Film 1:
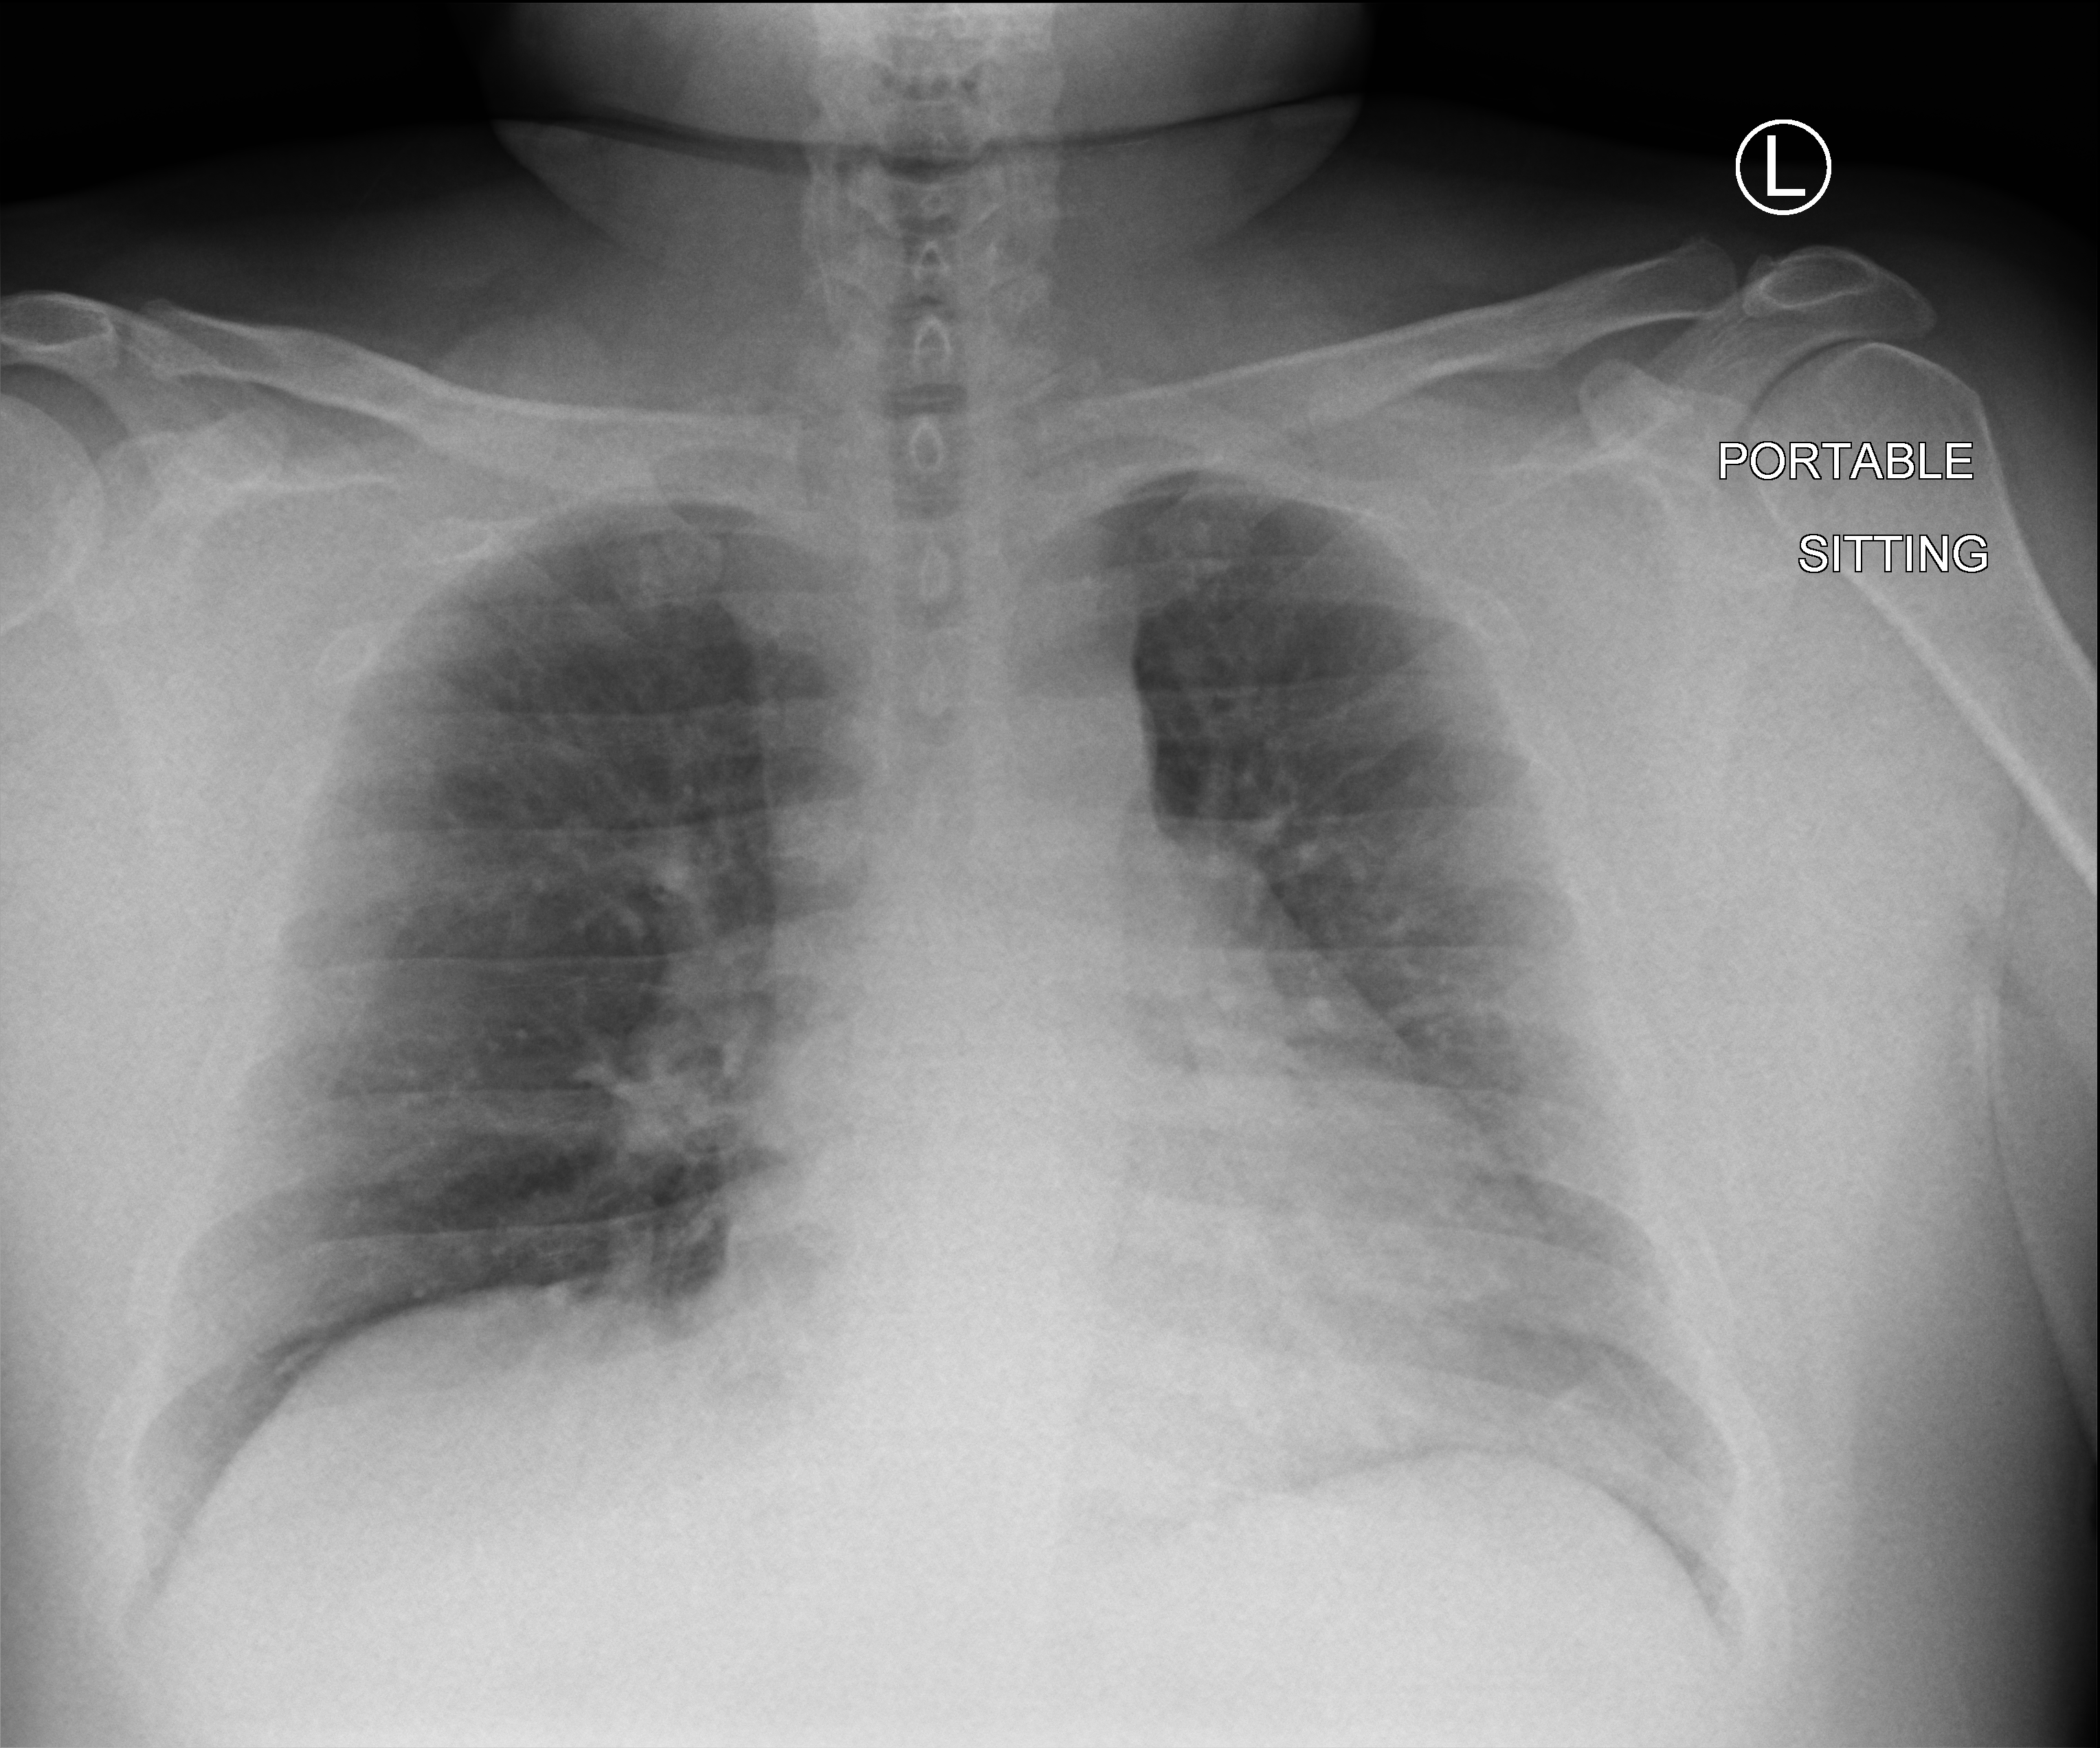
Frontal chest film.
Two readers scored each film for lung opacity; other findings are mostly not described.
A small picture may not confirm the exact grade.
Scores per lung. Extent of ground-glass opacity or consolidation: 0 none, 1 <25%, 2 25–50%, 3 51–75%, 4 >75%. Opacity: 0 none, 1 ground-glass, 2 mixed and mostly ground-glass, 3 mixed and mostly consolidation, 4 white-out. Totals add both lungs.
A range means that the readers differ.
Right lung extent 0, opacity 0; left lung extent 0, opacity 0. Mean totals: extent 0 of 8, opacity 0 of 8.
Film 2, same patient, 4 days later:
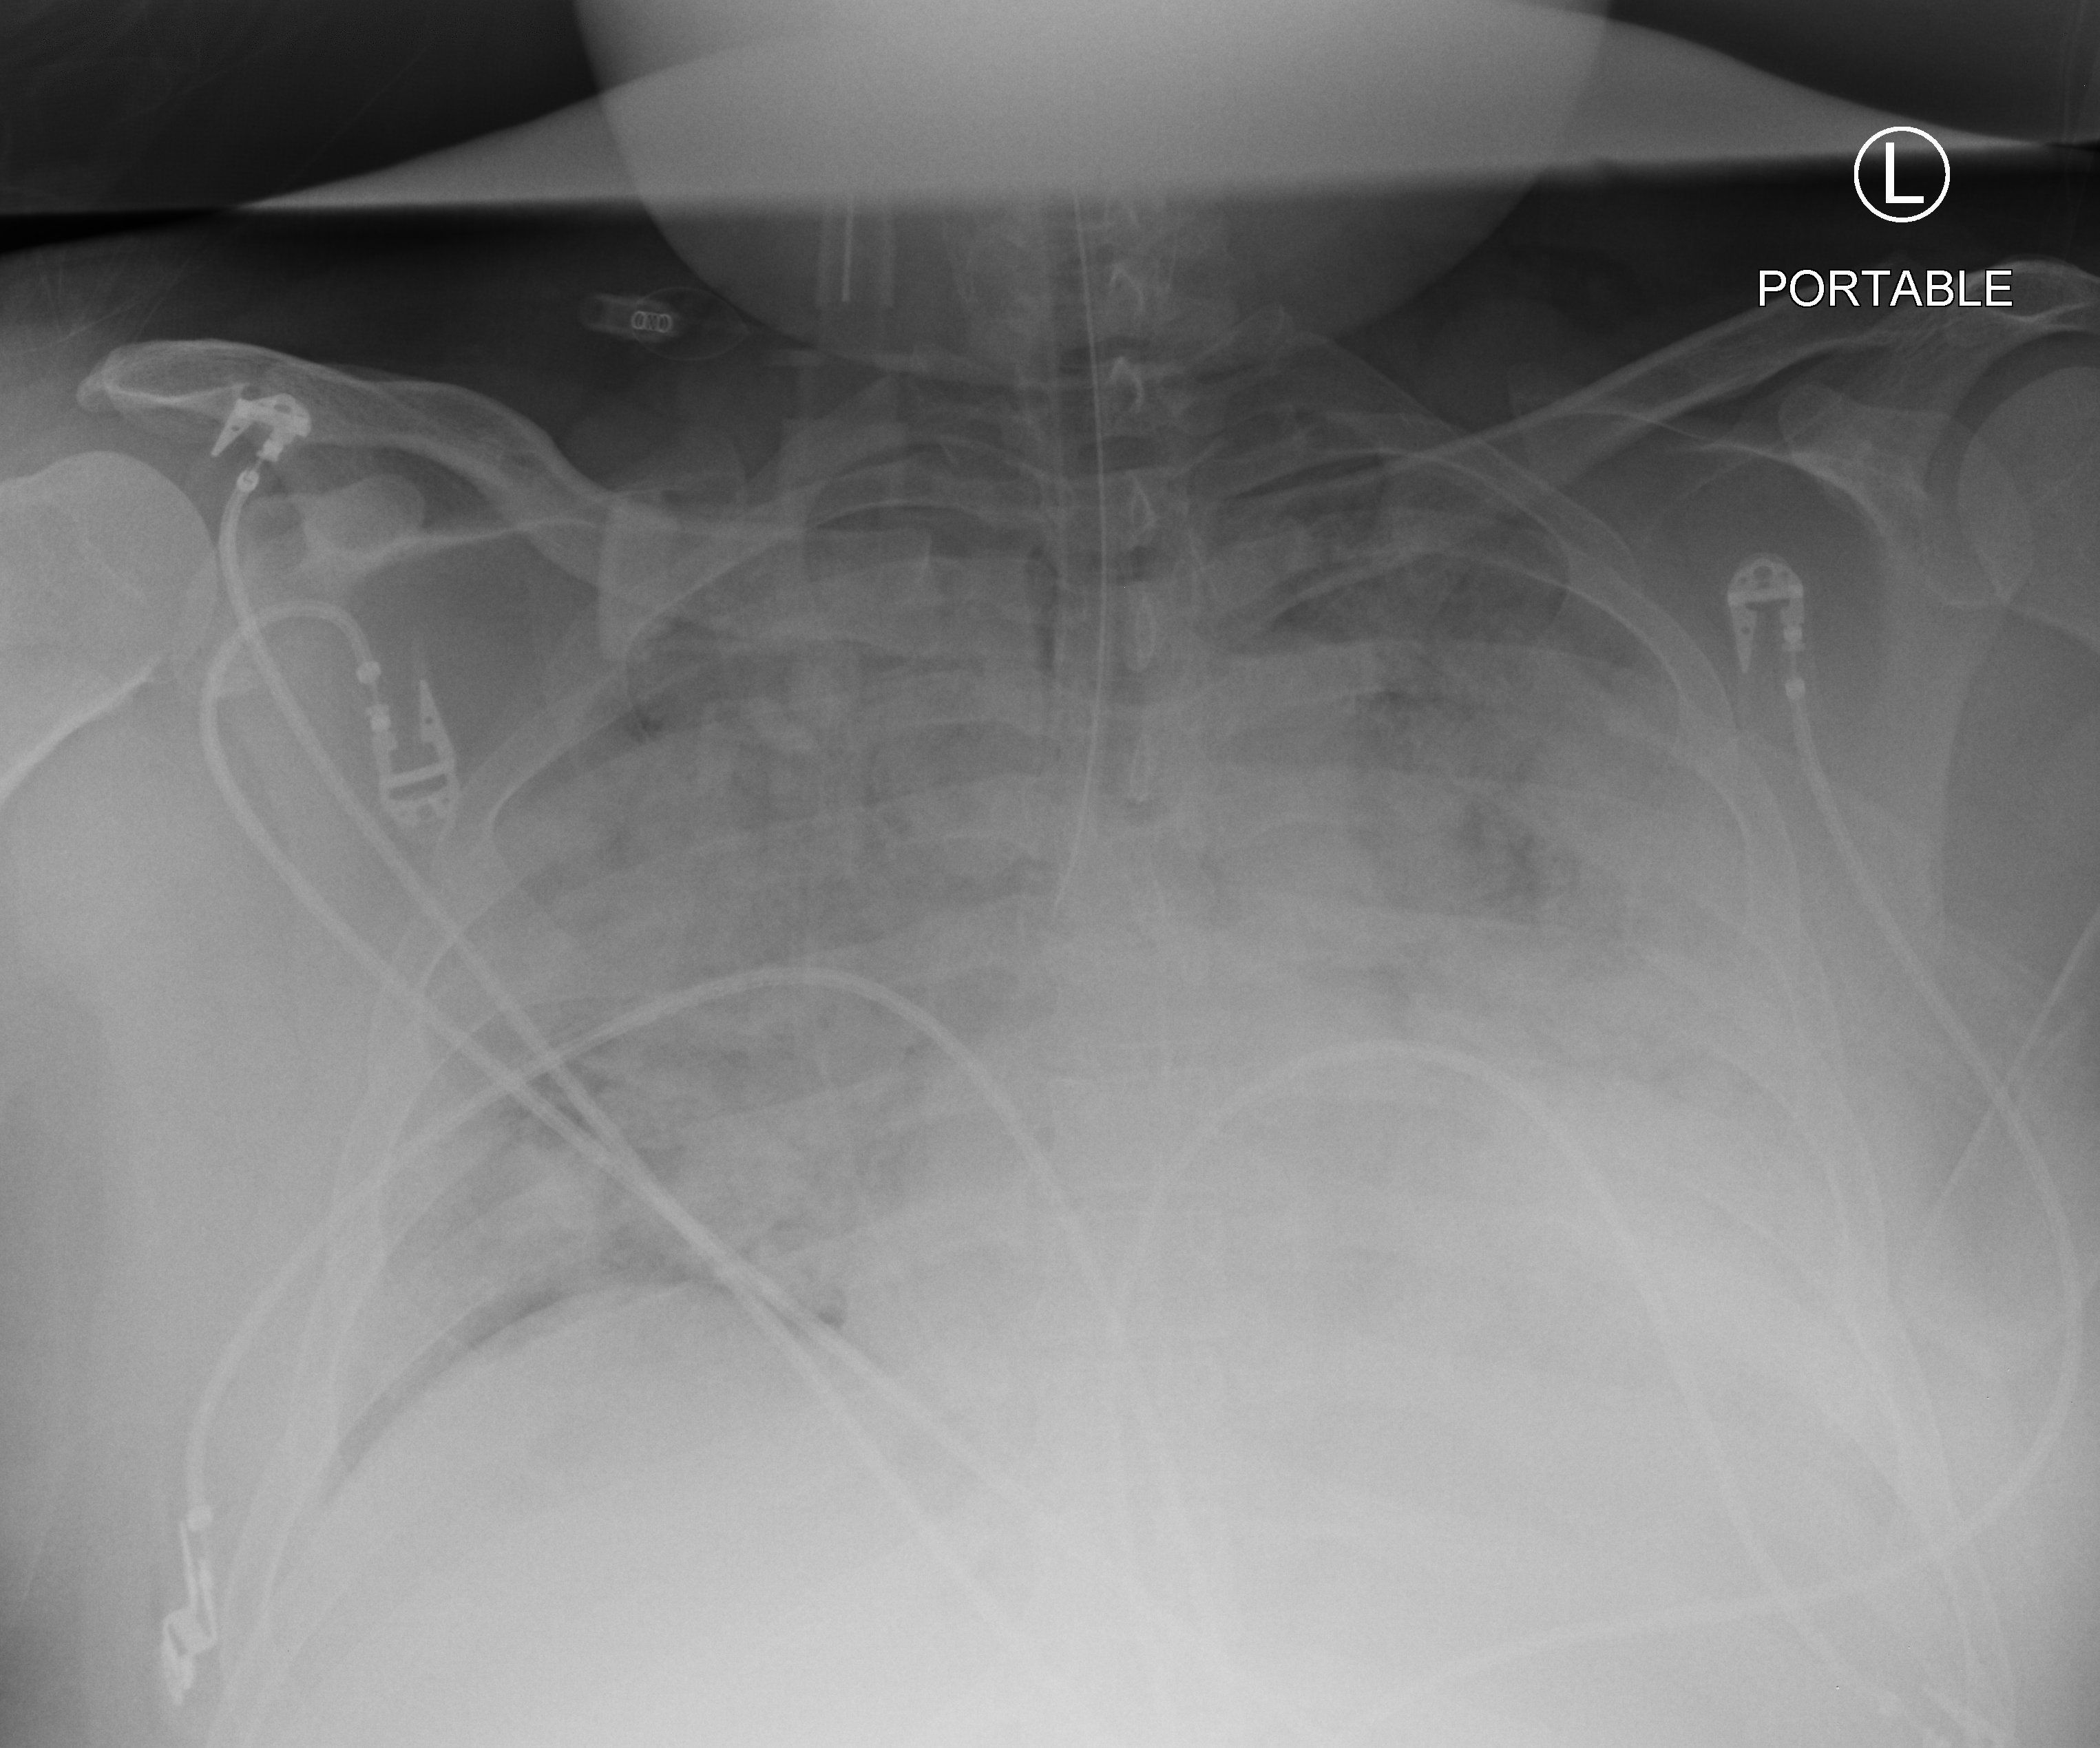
Right lung extent 4, opacity 4; left lung extent 4, opacity 4. Mean totals: extent 8 of 8, opacity 8 of 8.
Mean total extent rose from 0 of 8 on the first film to 8 on the last.